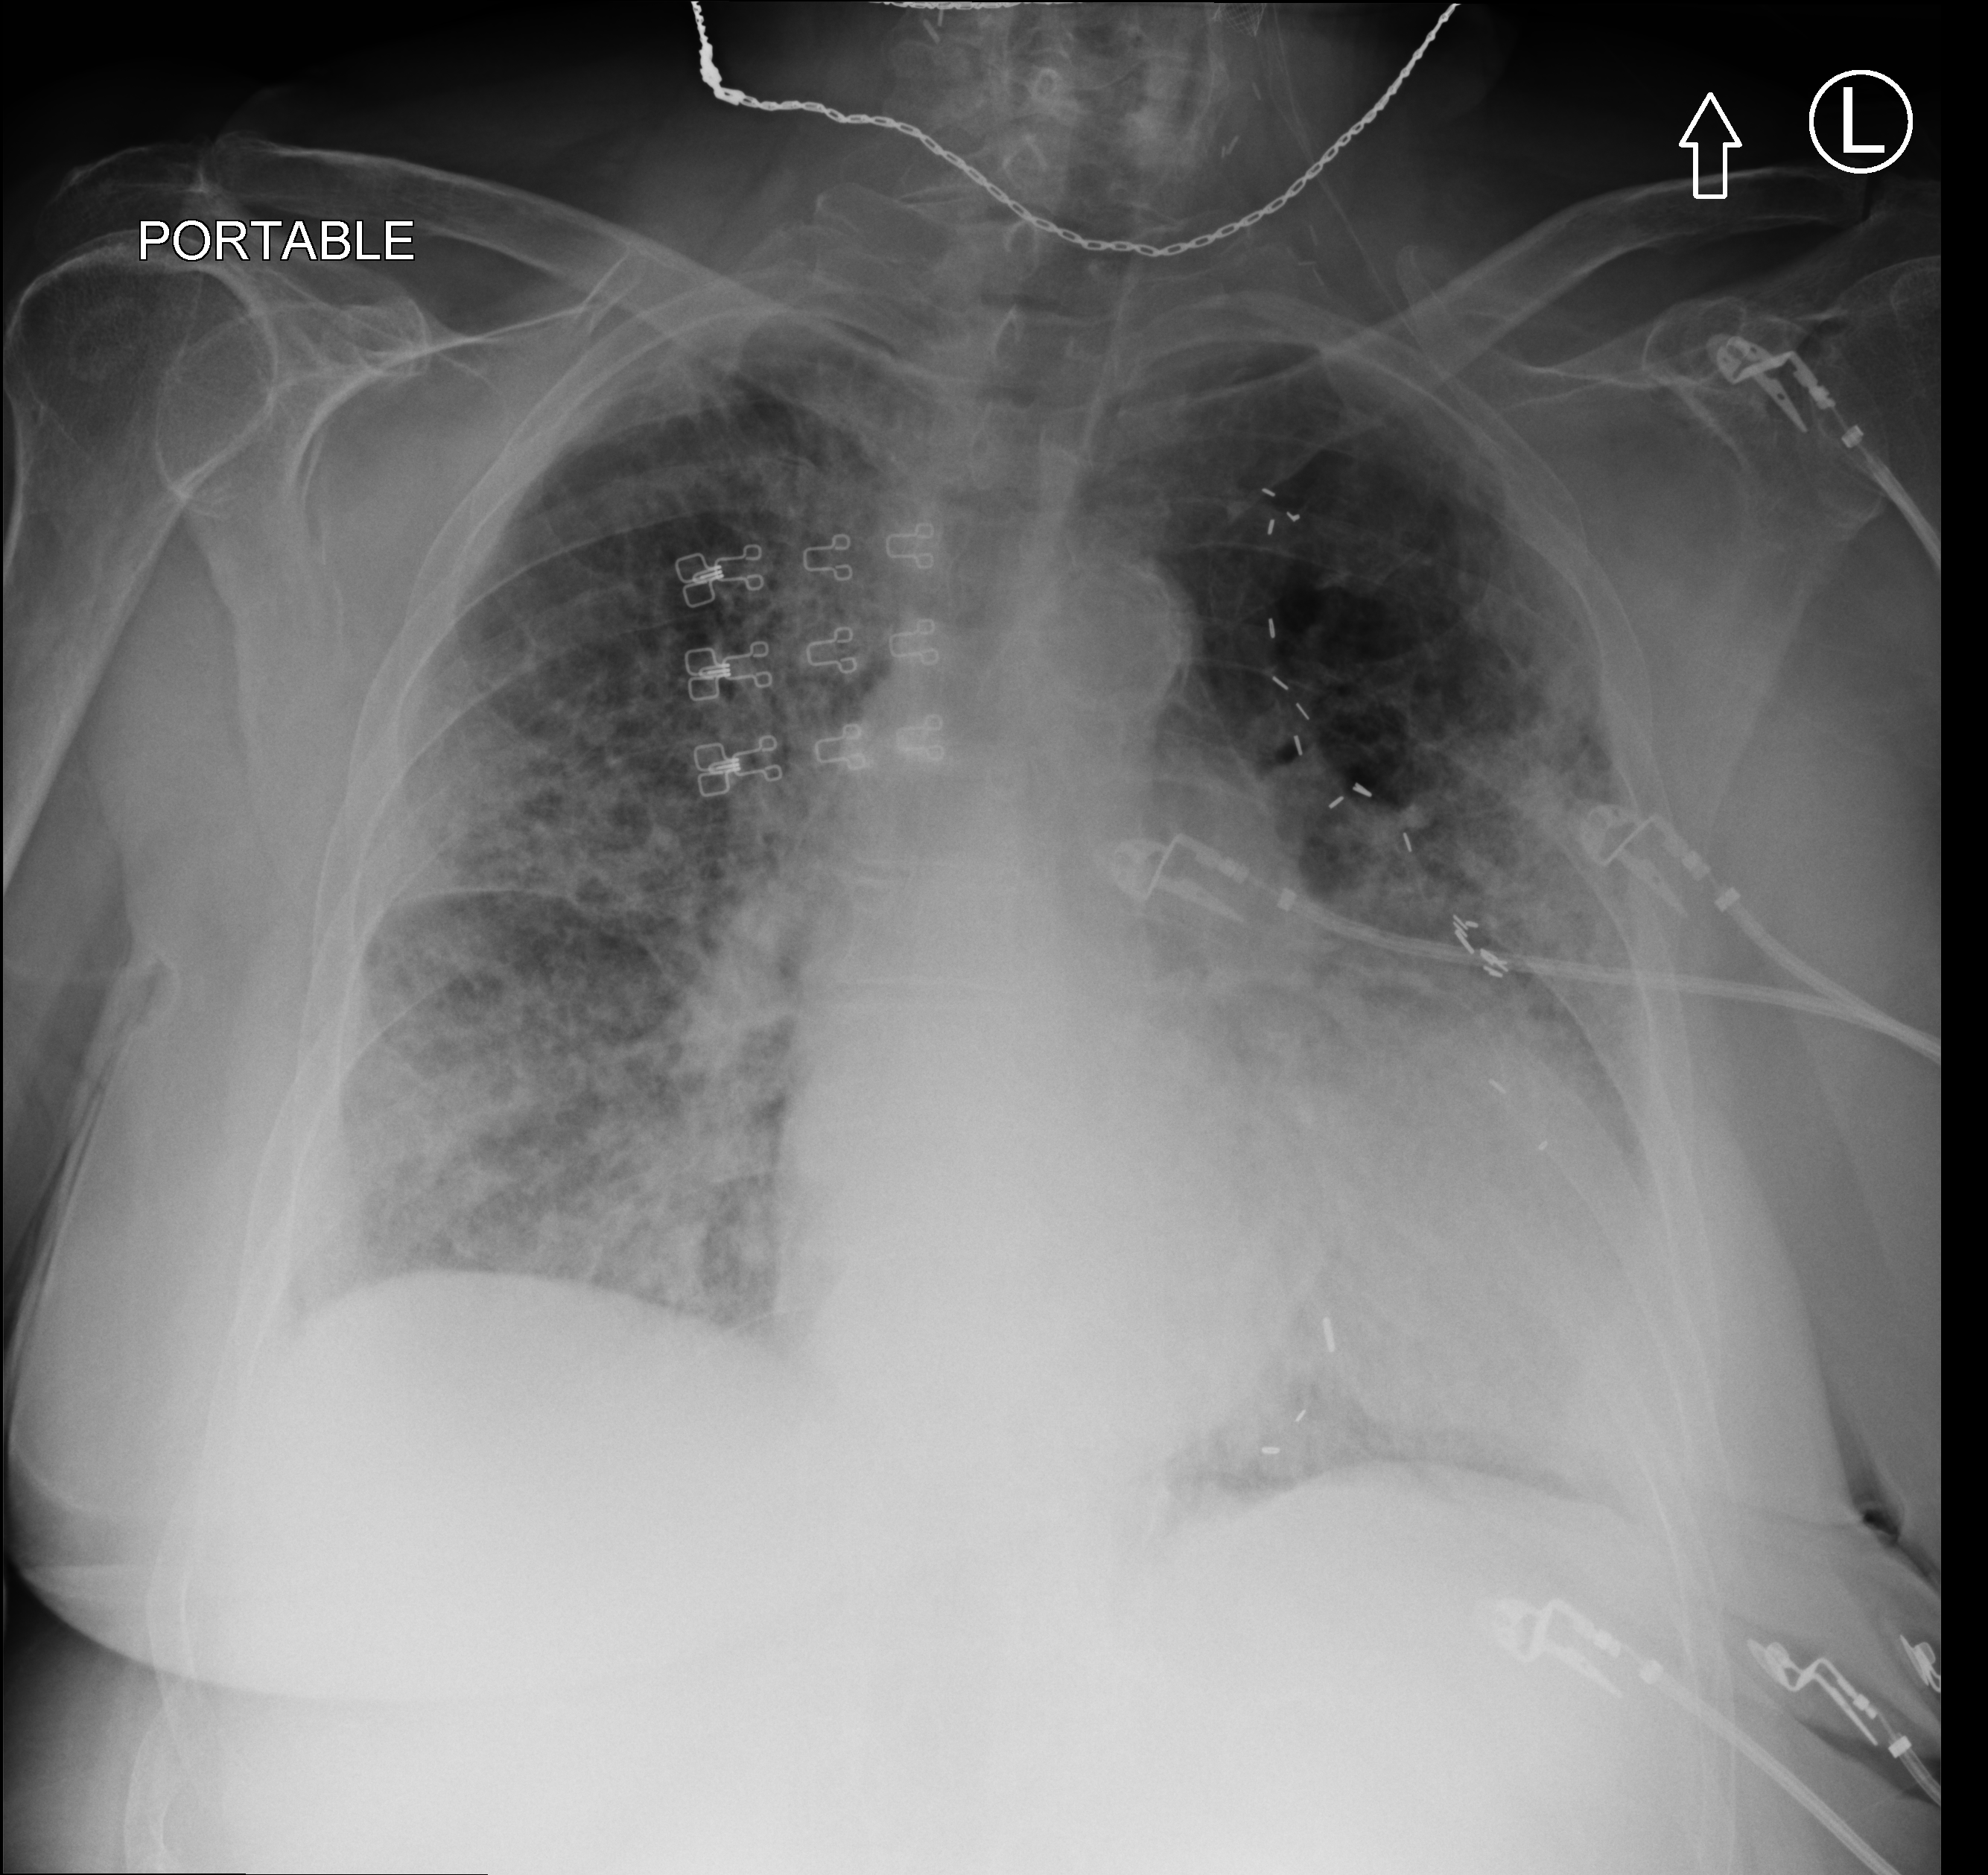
Frontal chest radiograph.
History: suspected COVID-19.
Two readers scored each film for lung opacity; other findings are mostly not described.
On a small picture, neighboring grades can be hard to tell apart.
Right lung: mixed opacity, mostly ground-glass, involving over 75%. Left lung: one reader saw mixed opacity, mostly ground-glass, involving 51–75%; the other saw mixed opacity, mostly consolidation, involving 51–75%.